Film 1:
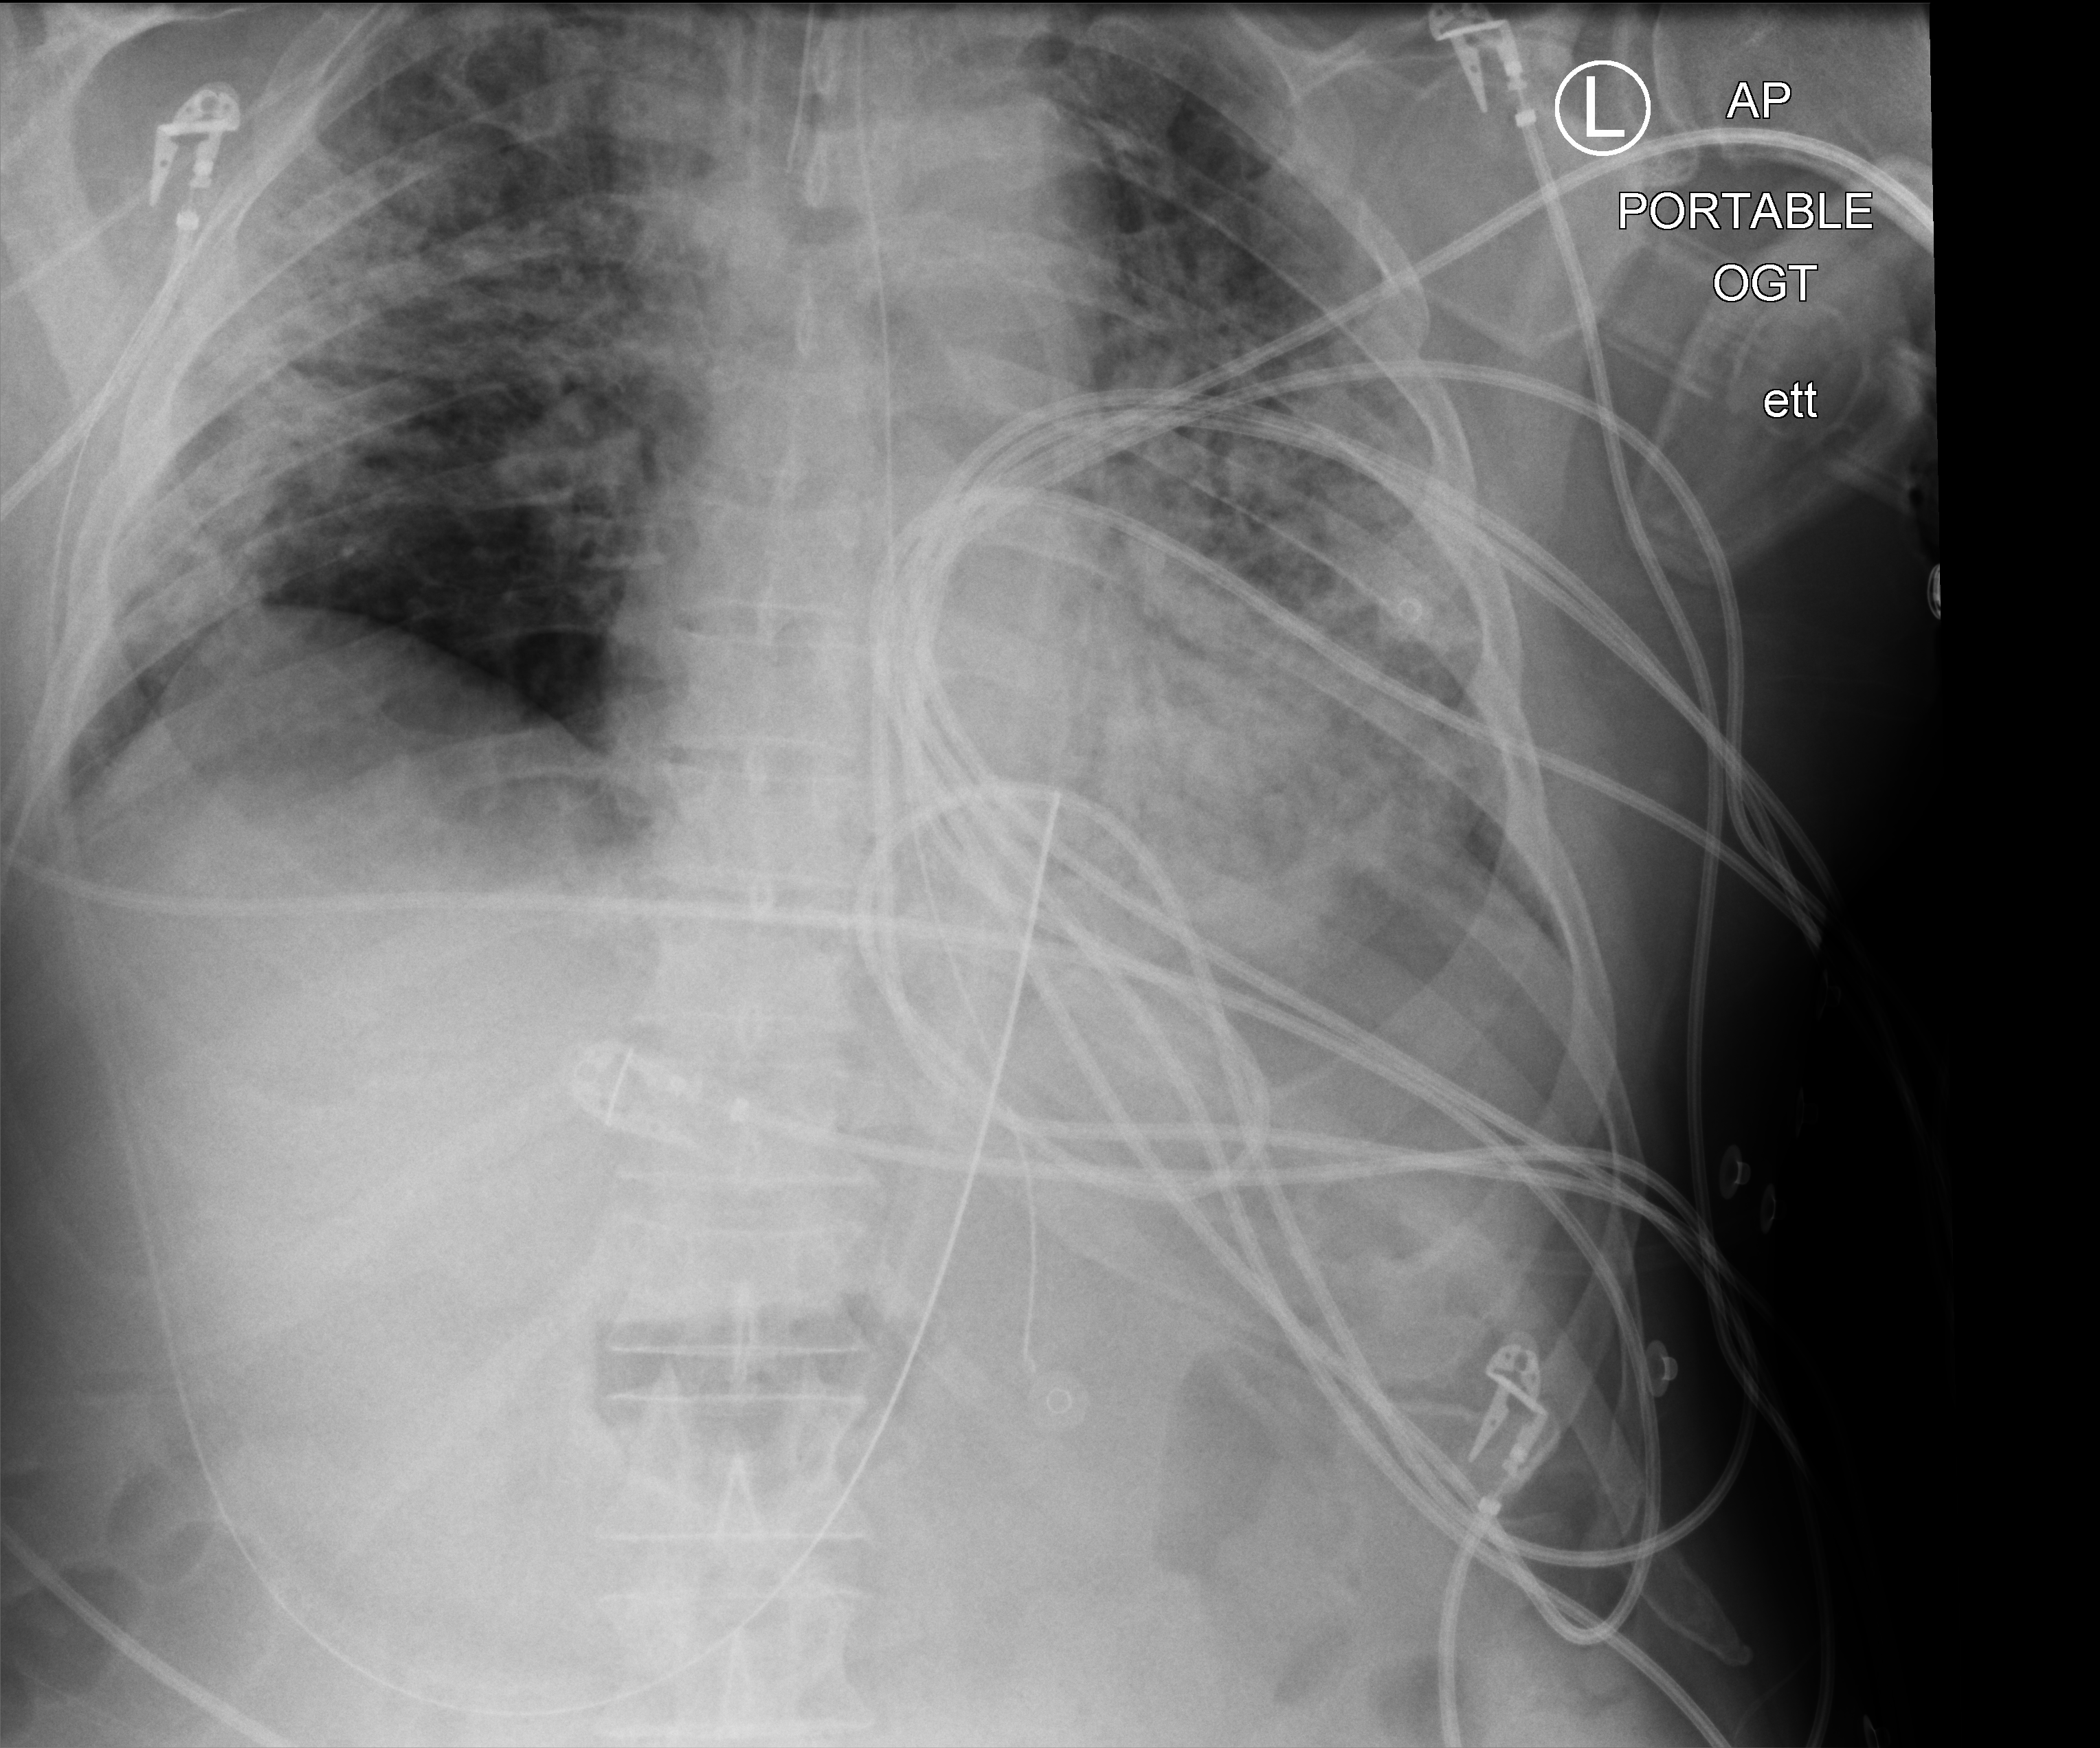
Chest X-ray, frontal view.
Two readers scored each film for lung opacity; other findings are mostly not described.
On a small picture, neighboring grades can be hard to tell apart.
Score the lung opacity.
Right lung: mixed opacity, mostly consolidation, involving over 75%. Left lung: mixed opacity, mostly consolidation, involving 51–100% (readers differ).
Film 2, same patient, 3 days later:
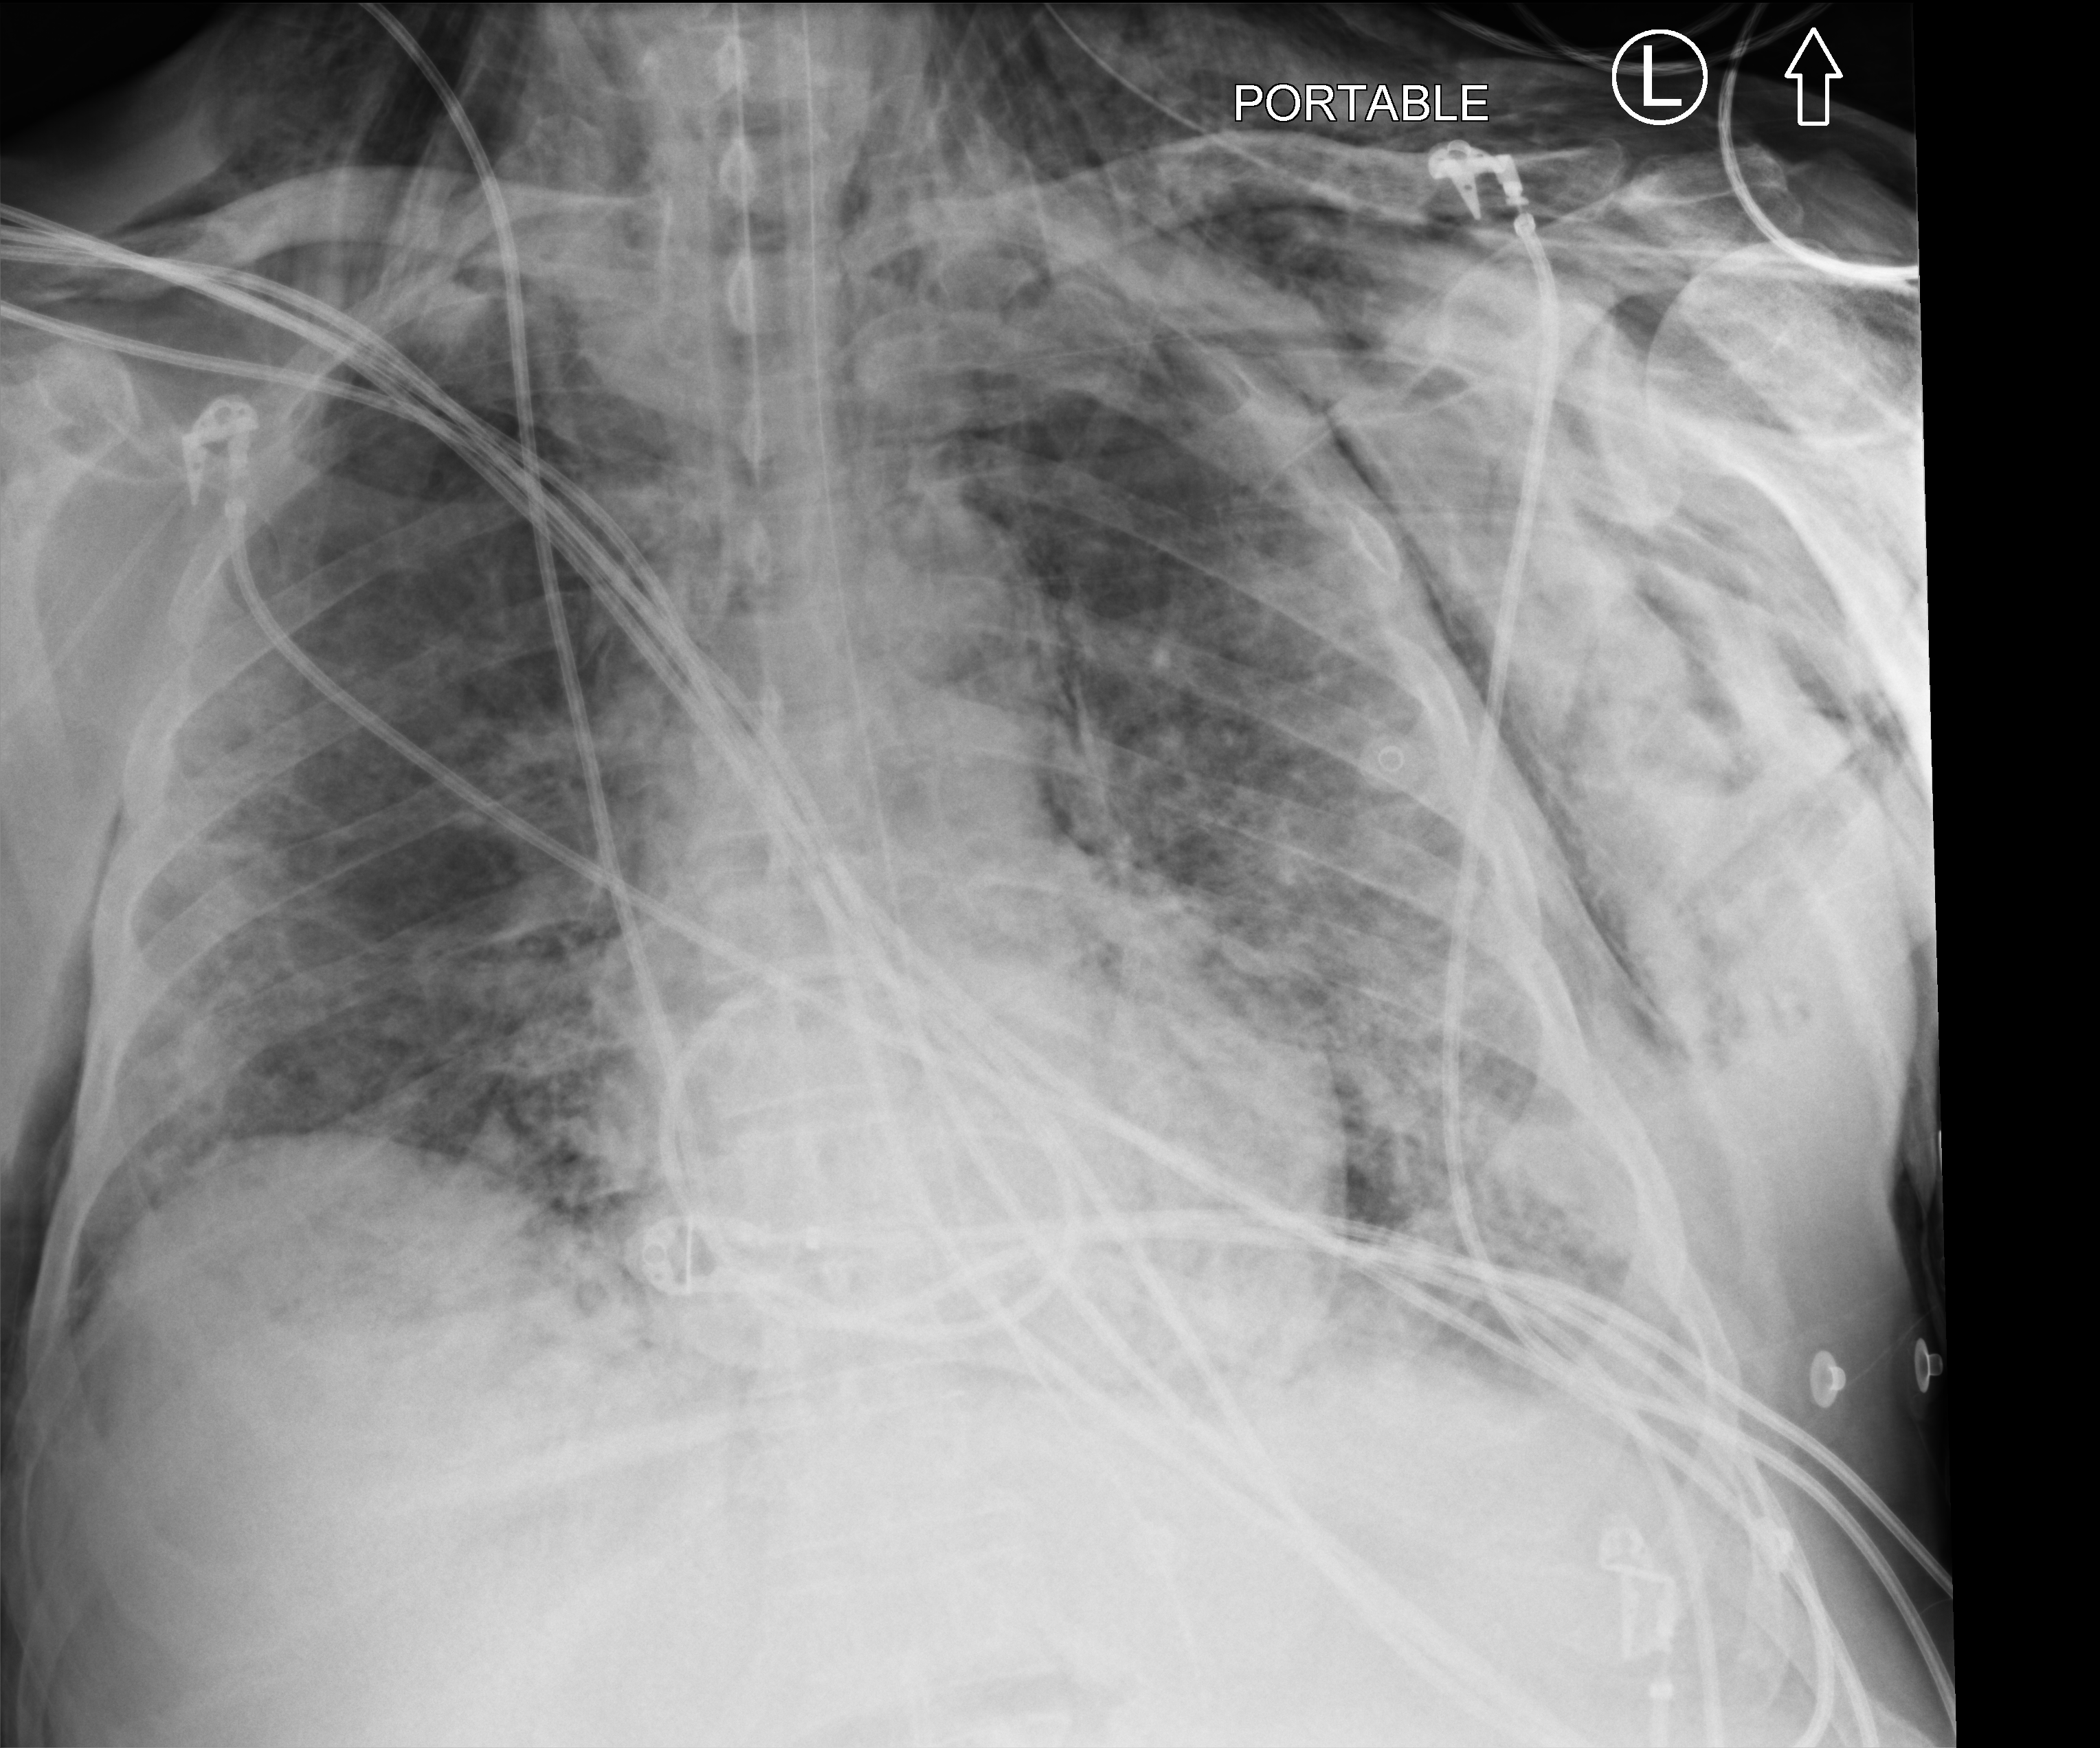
Right lung: one reader saw mixed opacity, mostly ground-glass, involving 25–50%; the other saw mixed opacity, mostly consolidation, involving 51–75%. Left lung: one reader saw mixed opacity, mostly ground-glass, involving 51–75%; the other saw mixed opacity, mostly consolidation, involving 51–75%.
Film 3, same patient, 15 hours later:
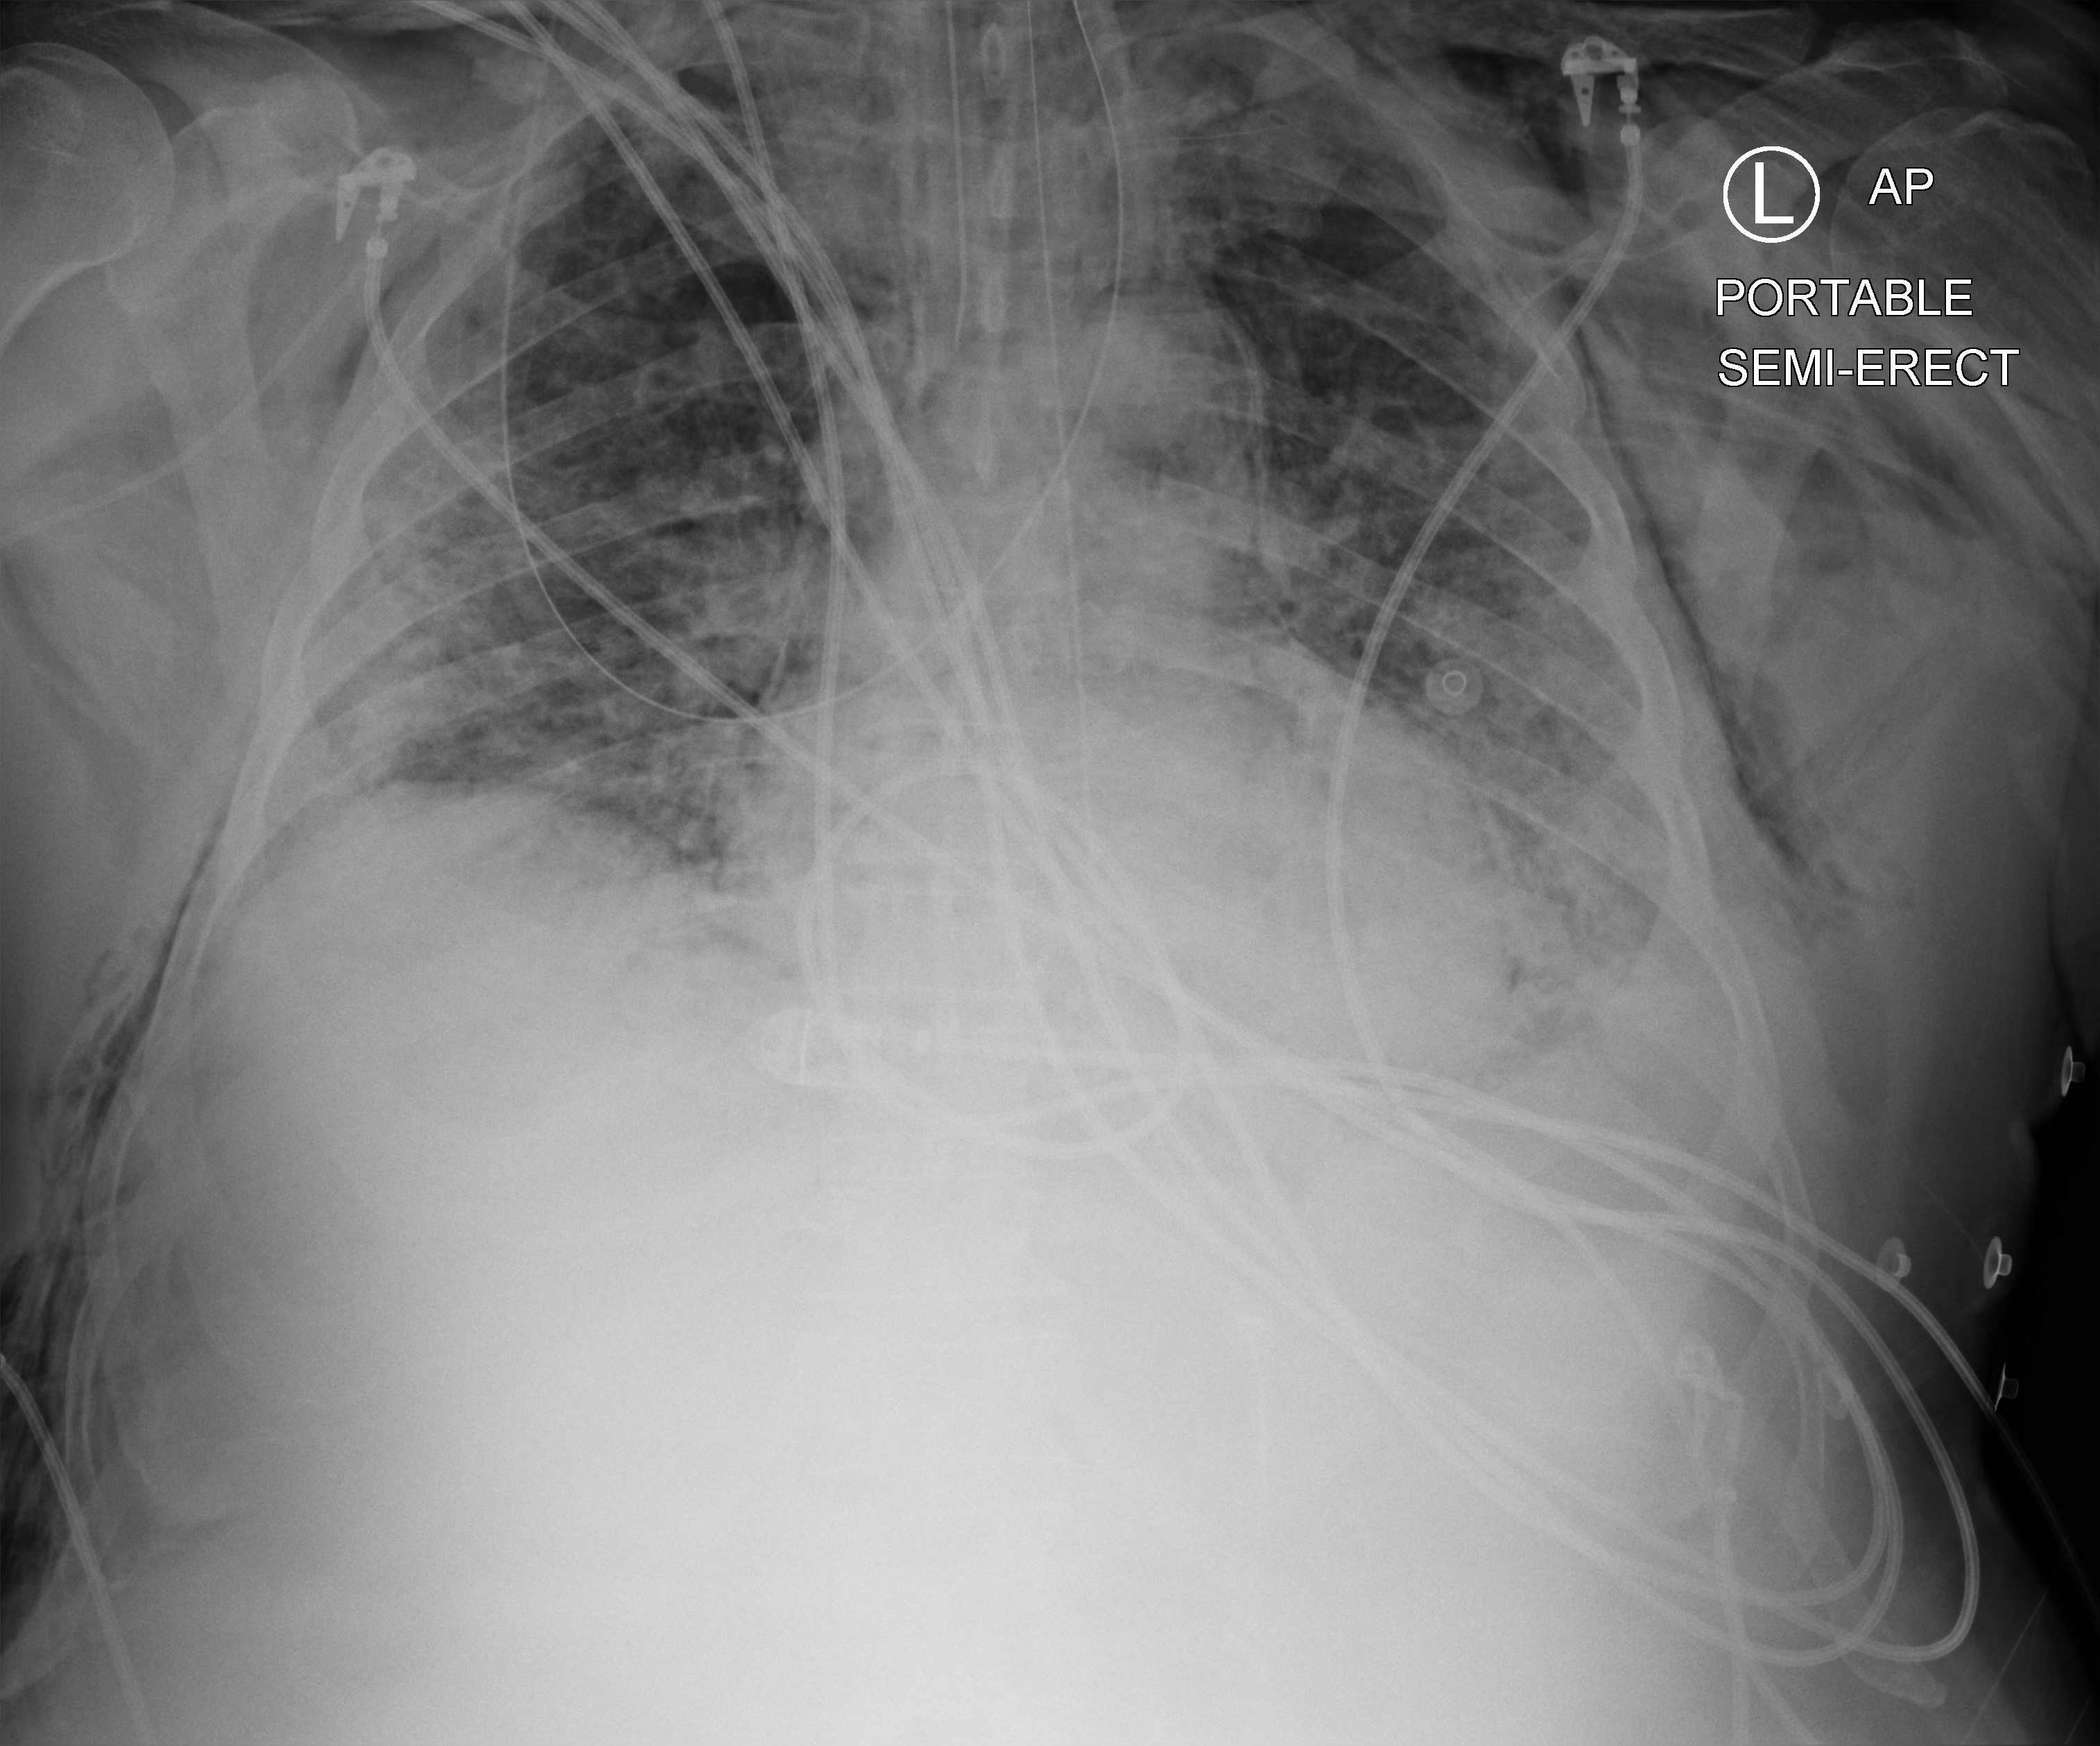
Right lung: one reader saw mixed opacity, mostly ground-glass, involving 25–50%; the other saw mixed opacity, mostly consolidation, involving 51–75%. Left lung: mixed opacity, mostly consolidation, involving 51–75%.
Mean total extent fell from 7.5 of 8 on the first film to 5.5 on the last.